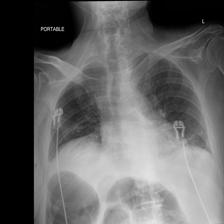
Frontal chest radiograph.
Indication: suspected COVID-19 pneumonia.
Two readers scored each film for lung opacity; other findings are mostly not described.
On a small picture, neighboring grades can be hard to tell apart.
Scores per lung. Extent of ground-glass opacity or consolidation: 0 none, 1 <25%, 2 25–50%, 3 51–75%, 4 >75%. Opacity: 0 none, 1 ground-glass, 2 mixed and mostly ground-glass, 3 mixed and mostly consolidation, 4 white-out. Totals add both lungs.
Reader 1: extent right 0, left 1 (total 1); opacity right 0, left 1 (total 1).
Reader 2: extent right 0, left 1 (total 1); opacity right 0, left 2 (total 2).